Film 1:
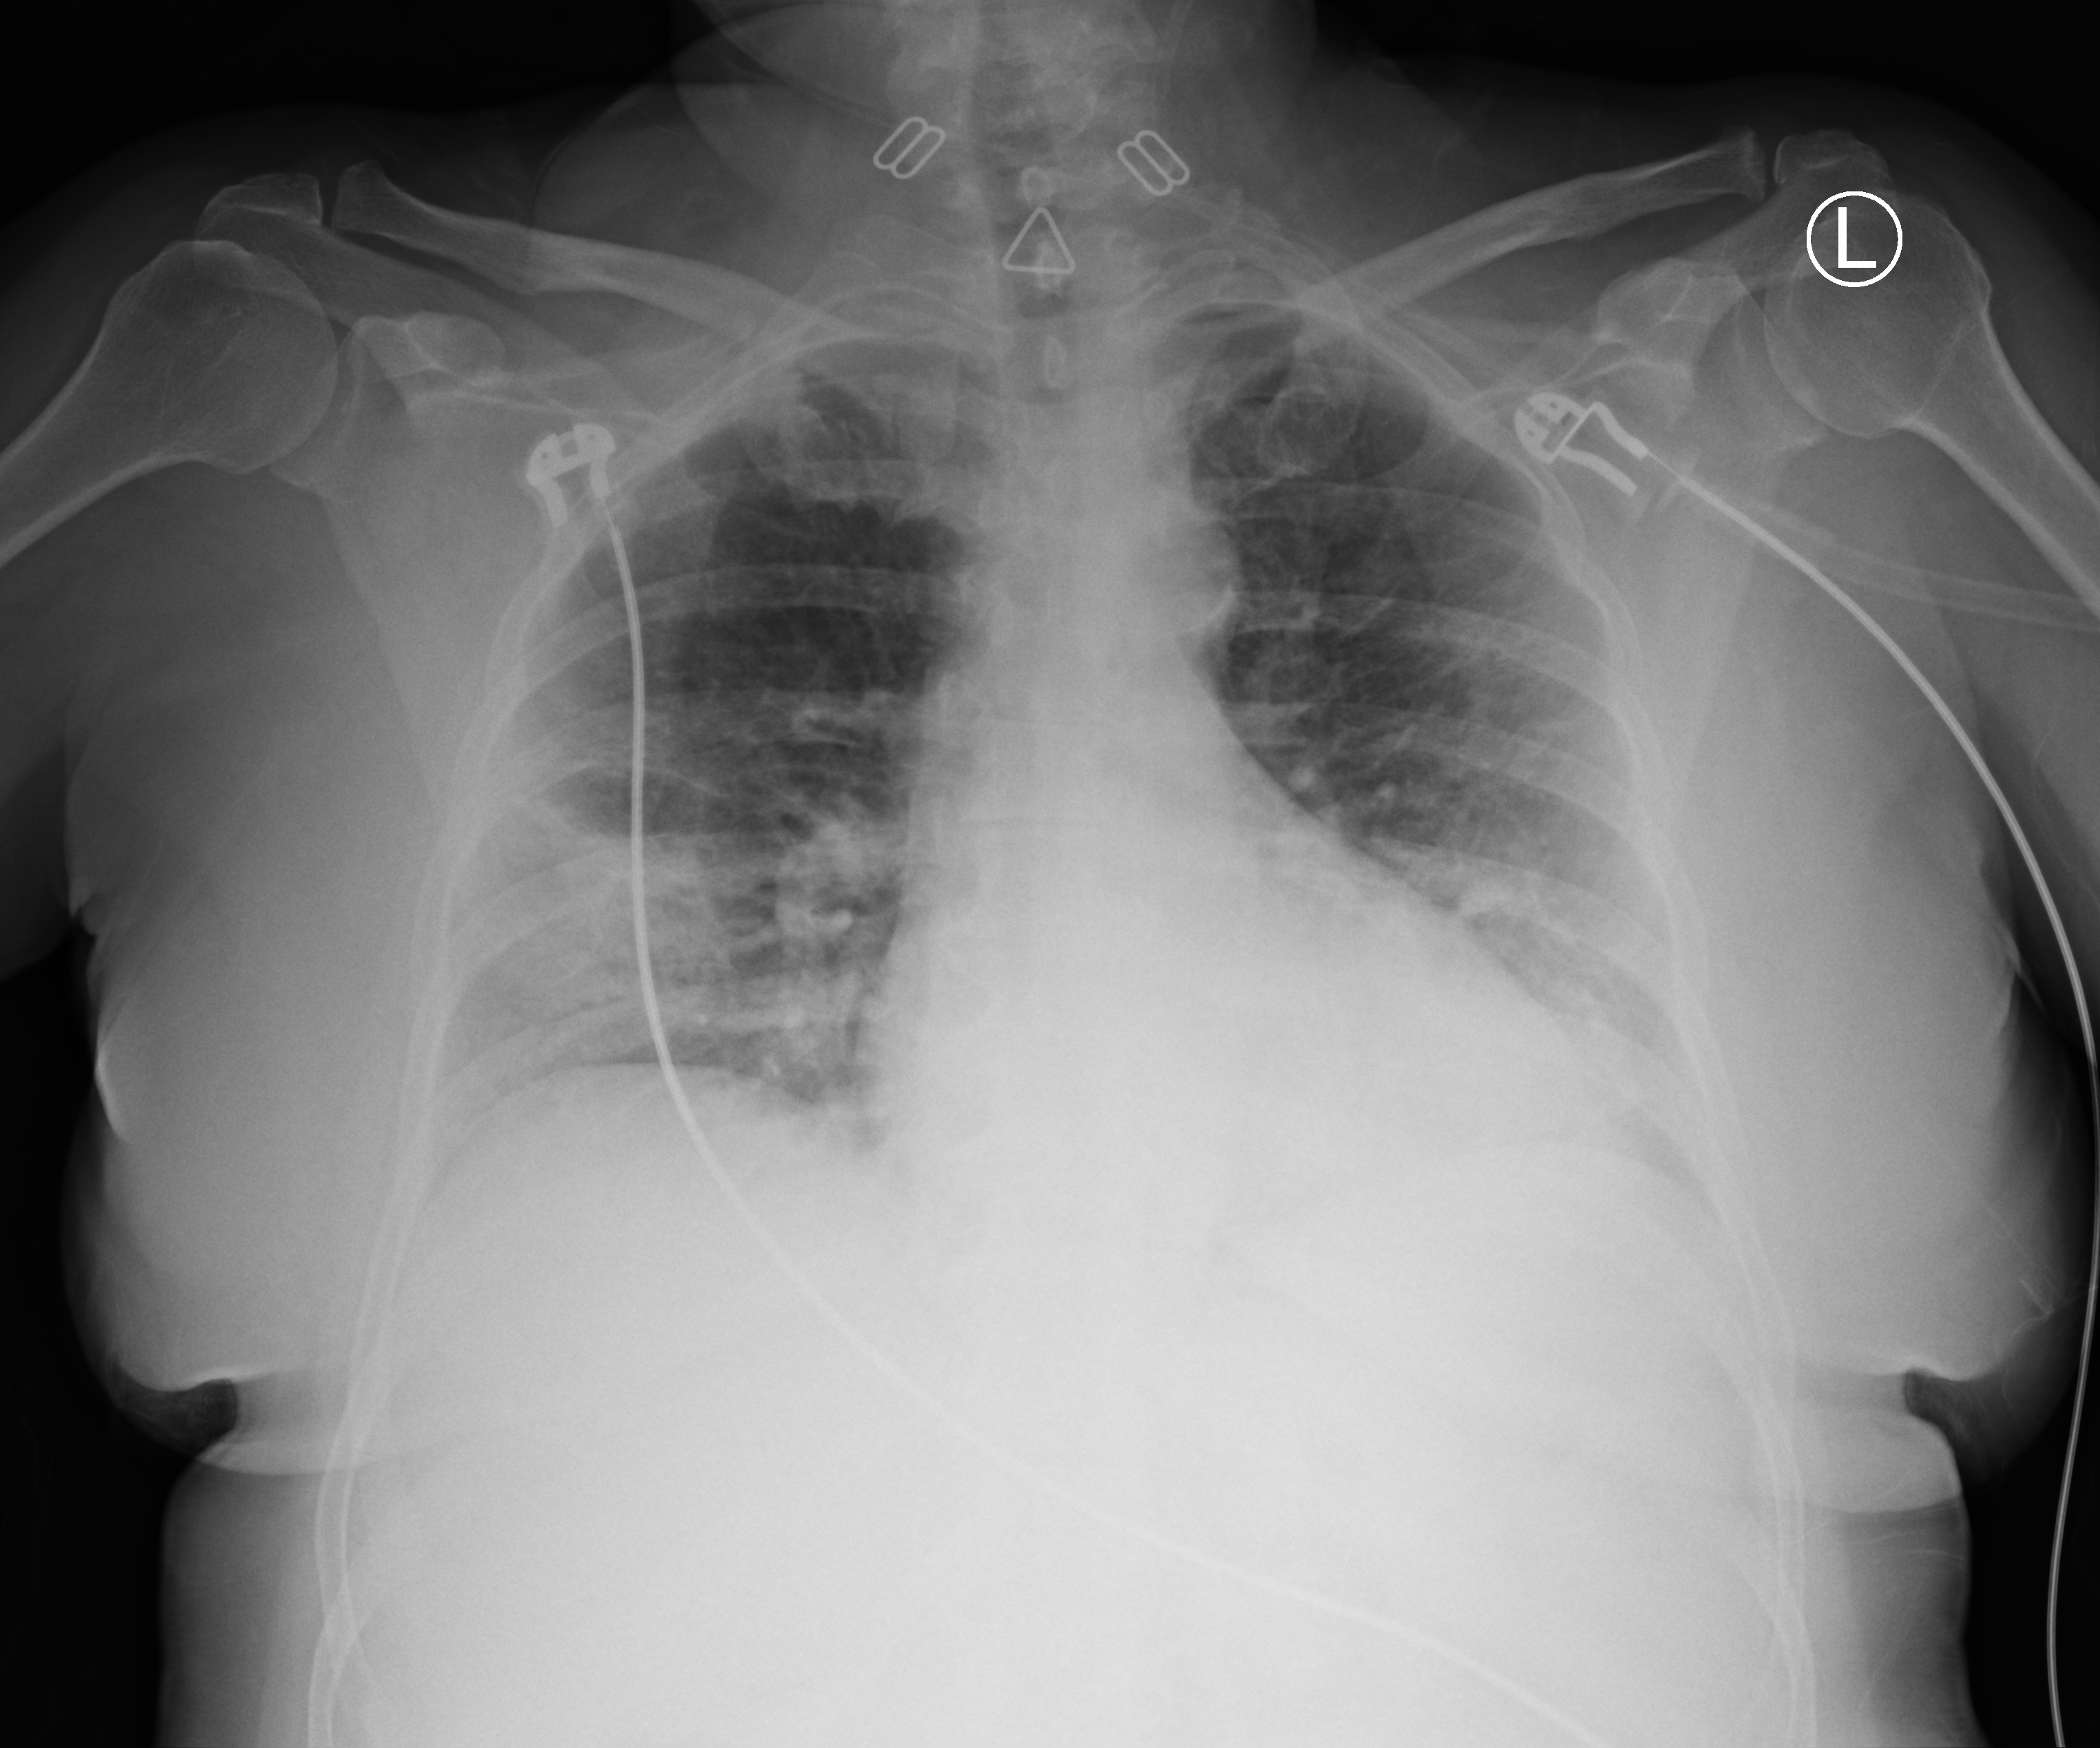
Frontal chest radiograph.
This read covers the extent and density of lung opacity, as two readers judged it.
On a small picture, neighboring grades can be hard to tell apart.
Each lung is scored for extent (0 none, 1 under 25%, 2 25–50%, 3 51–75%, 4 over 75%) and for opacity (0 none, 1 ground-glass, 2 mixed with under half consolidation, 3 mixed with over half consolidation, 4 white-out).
Reader 1: extent right 2, left 2 (total 4); opacity right 2, left 1 (total 3).
Reader 2: extent right 2, left 2 (total 4); opacity right 1, left 1 (total 2).
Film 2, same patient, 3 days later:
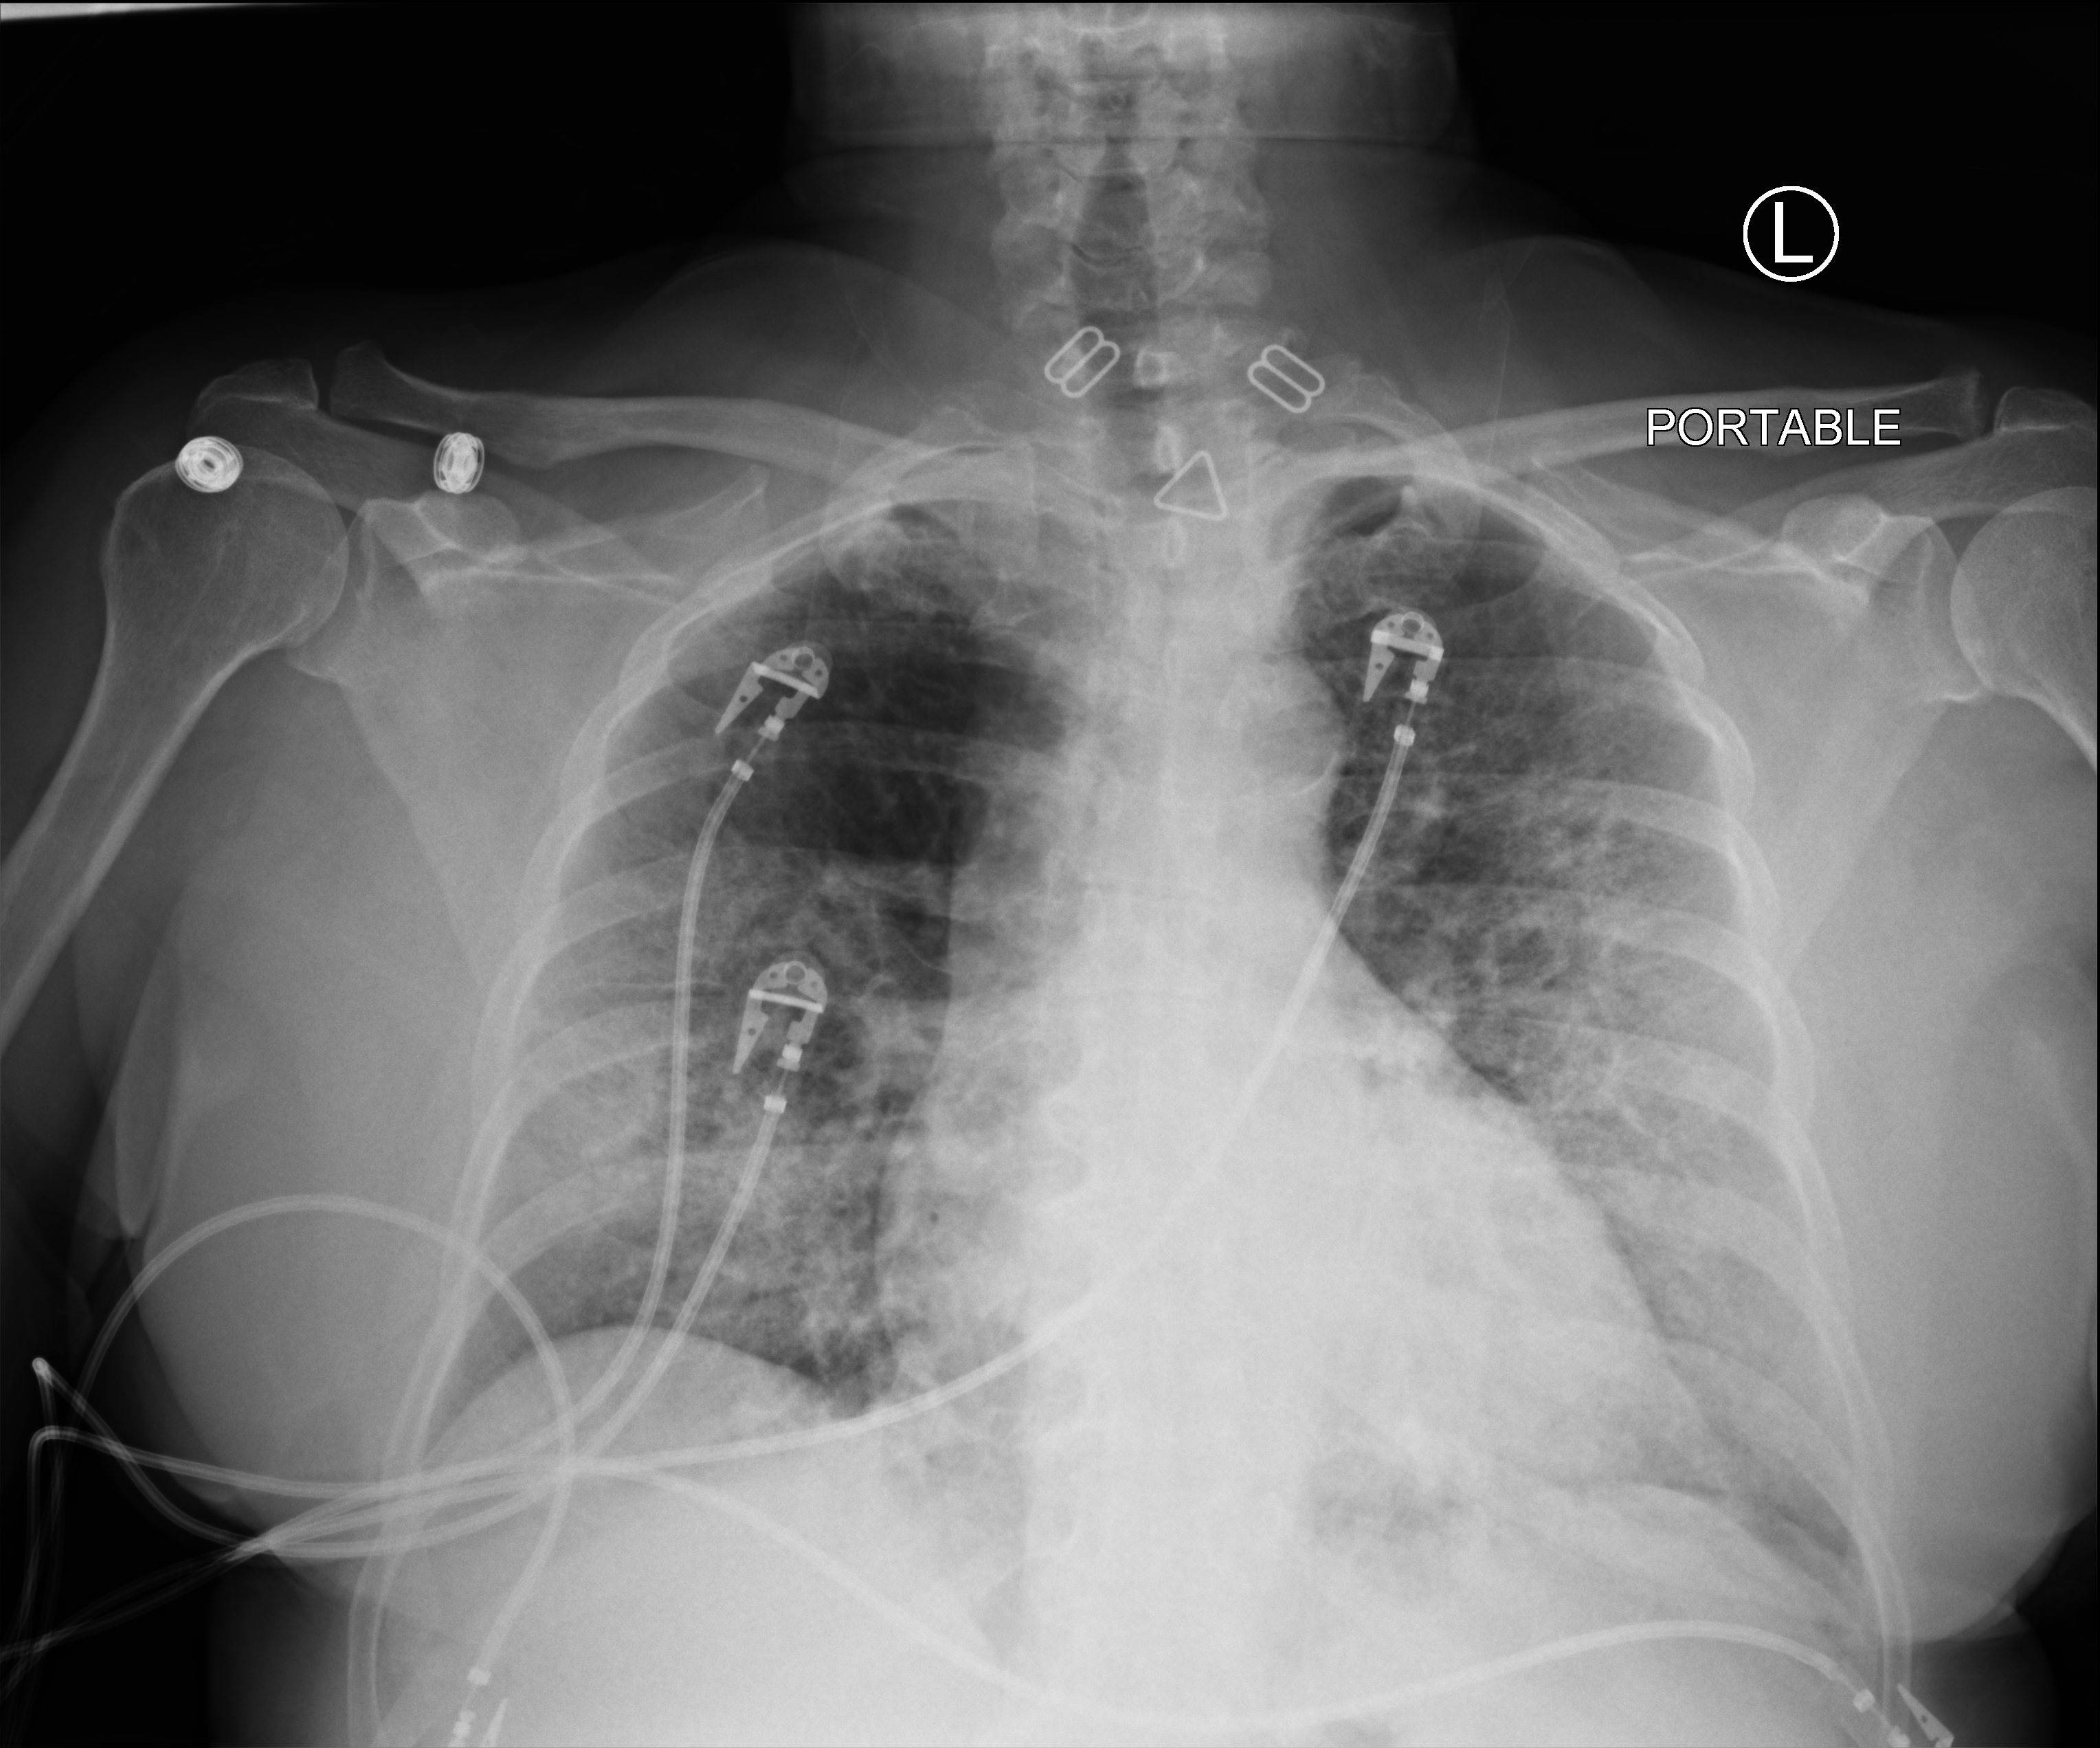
Reader 1: extent right 3, left 3 (total 6); opacity right 2, left 1 (total 3).
Reader 2: extent right 3, left 3 (total 6); opacity right 1, left 2 (total 3).
From the first film to the last, mean total extent rose from 4 to 6 of 8.